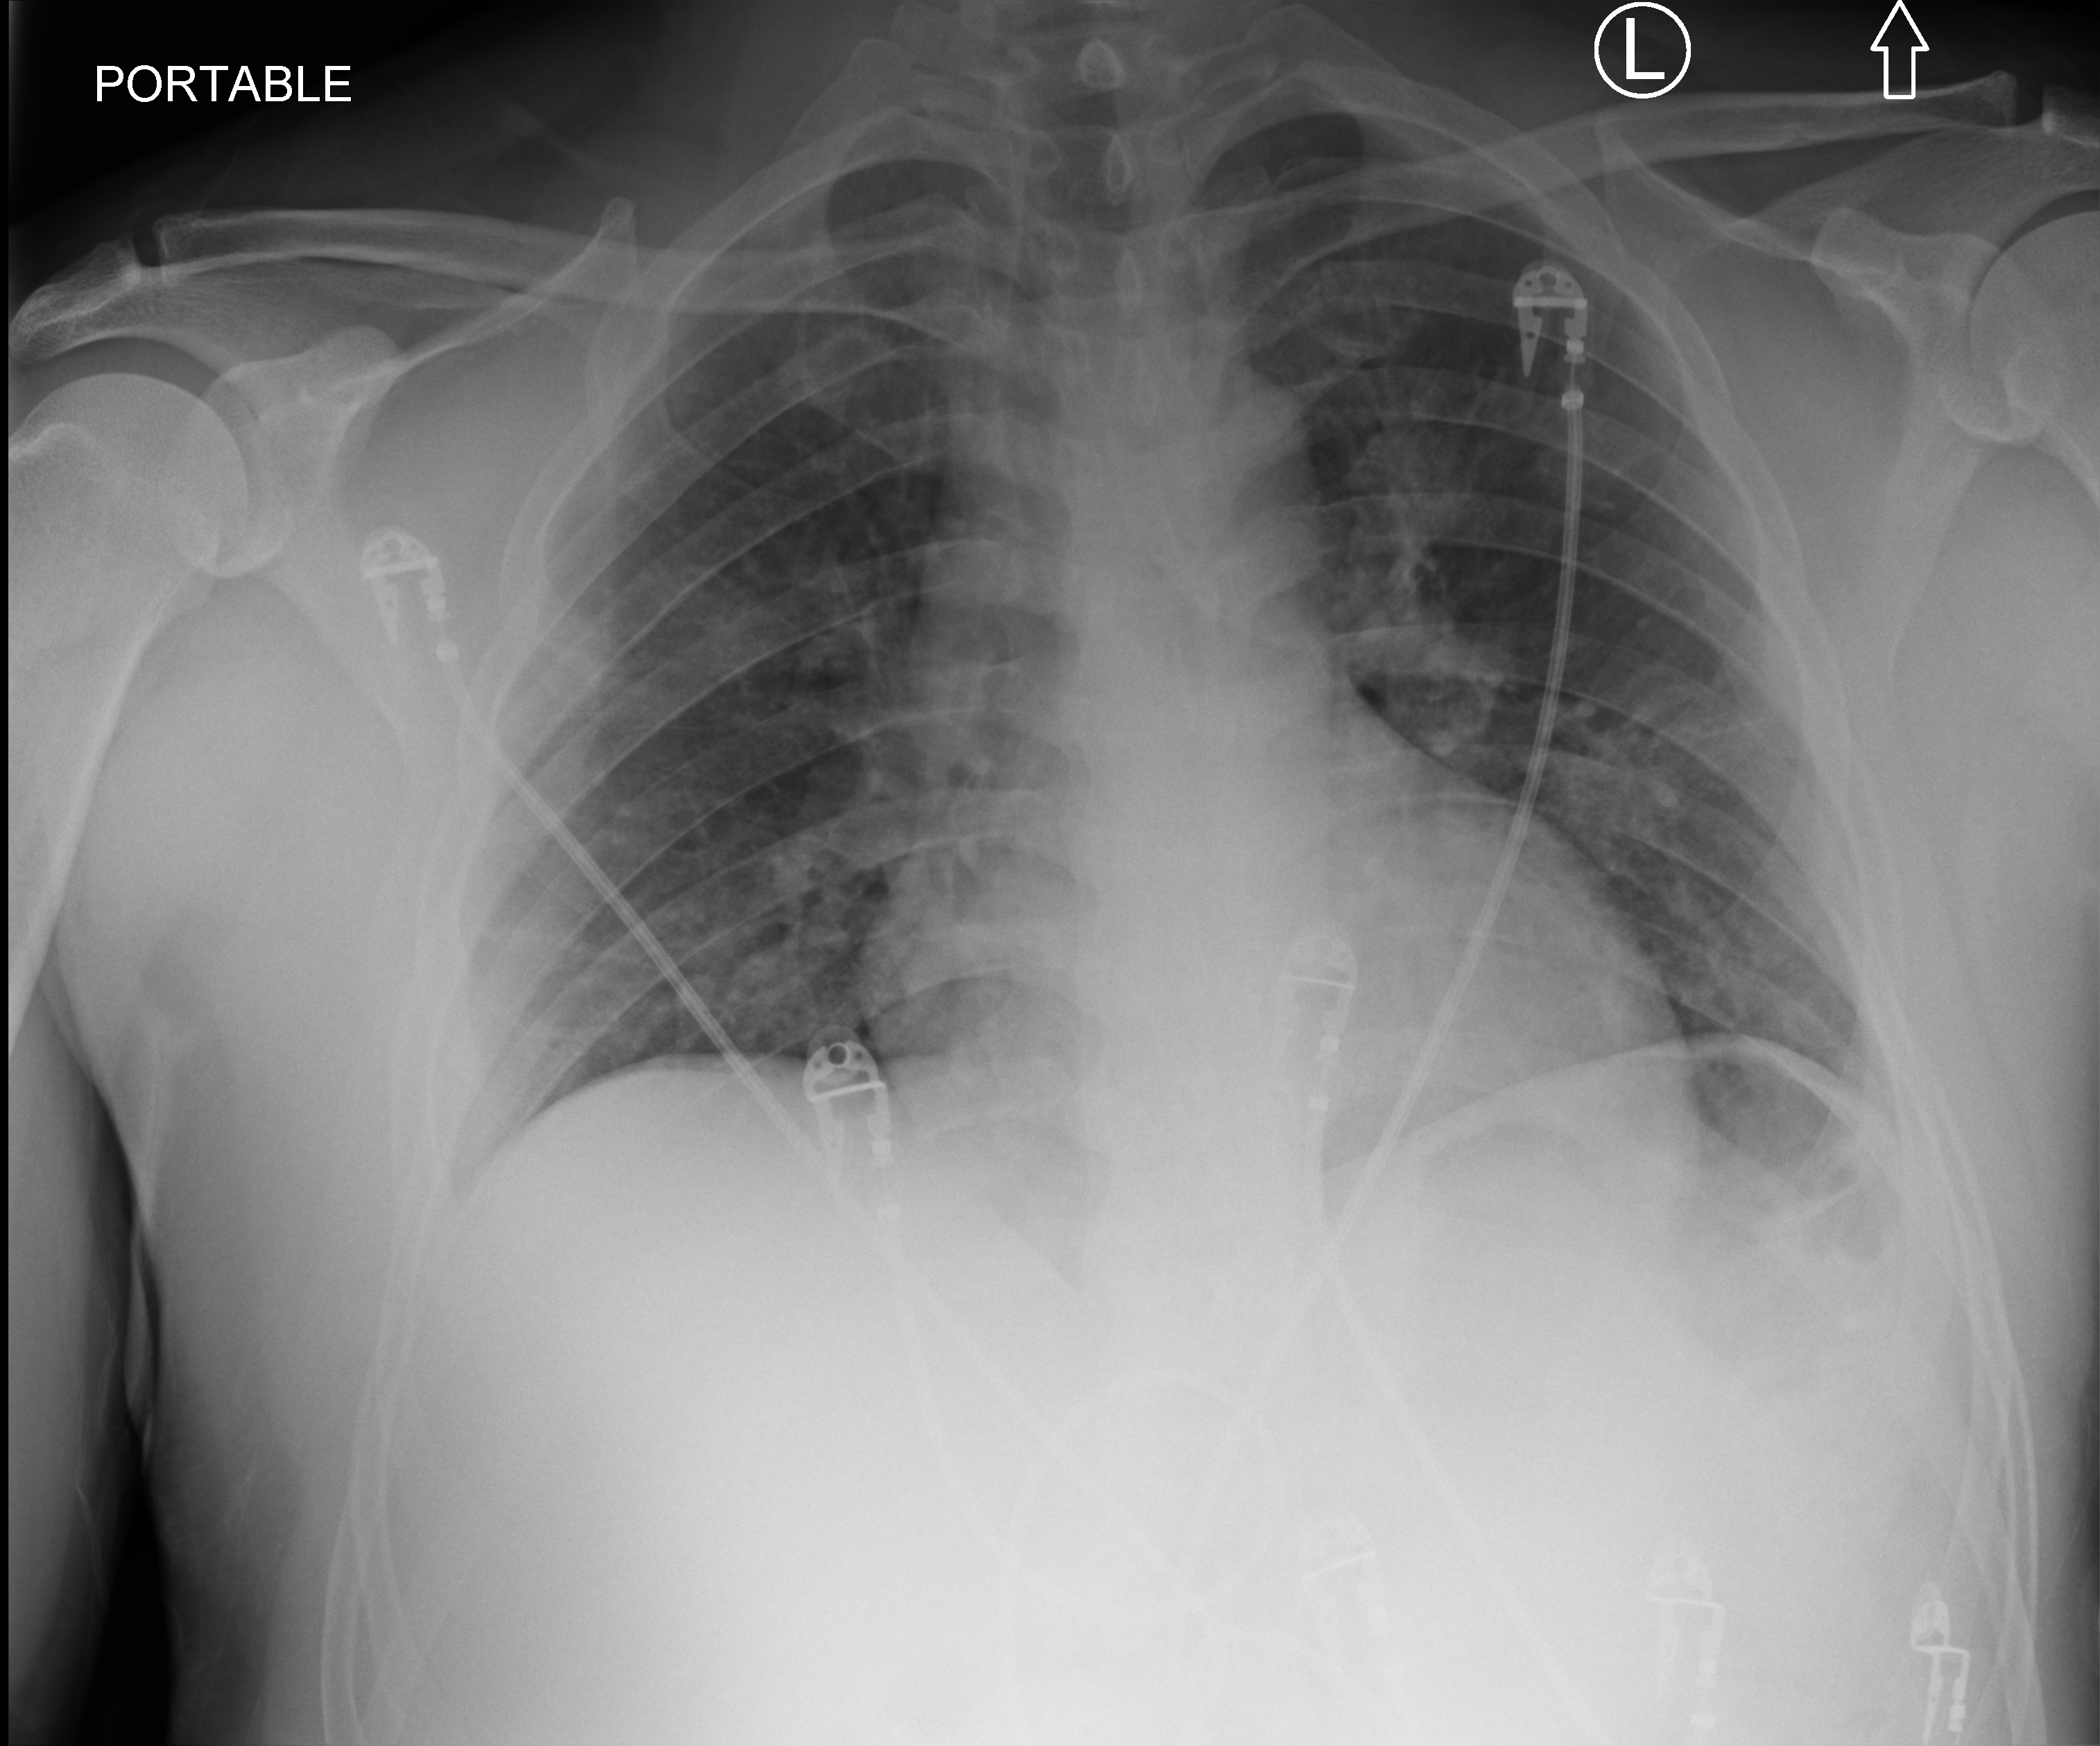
Frontal chest radiograph.
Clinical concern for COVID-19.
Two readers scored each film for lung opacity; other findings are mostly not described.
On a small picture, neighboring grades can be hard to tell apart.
Right lung: one reader saw mixed opacity, mostly ground-glass, involving 25–50%; the other saw ground-glass opacity, involving under 25%. Left lung: one reader saw mixed opacity, mostly ground-glass, involving 25–50%; the other saw ground-glass opacity, involving under 25%.